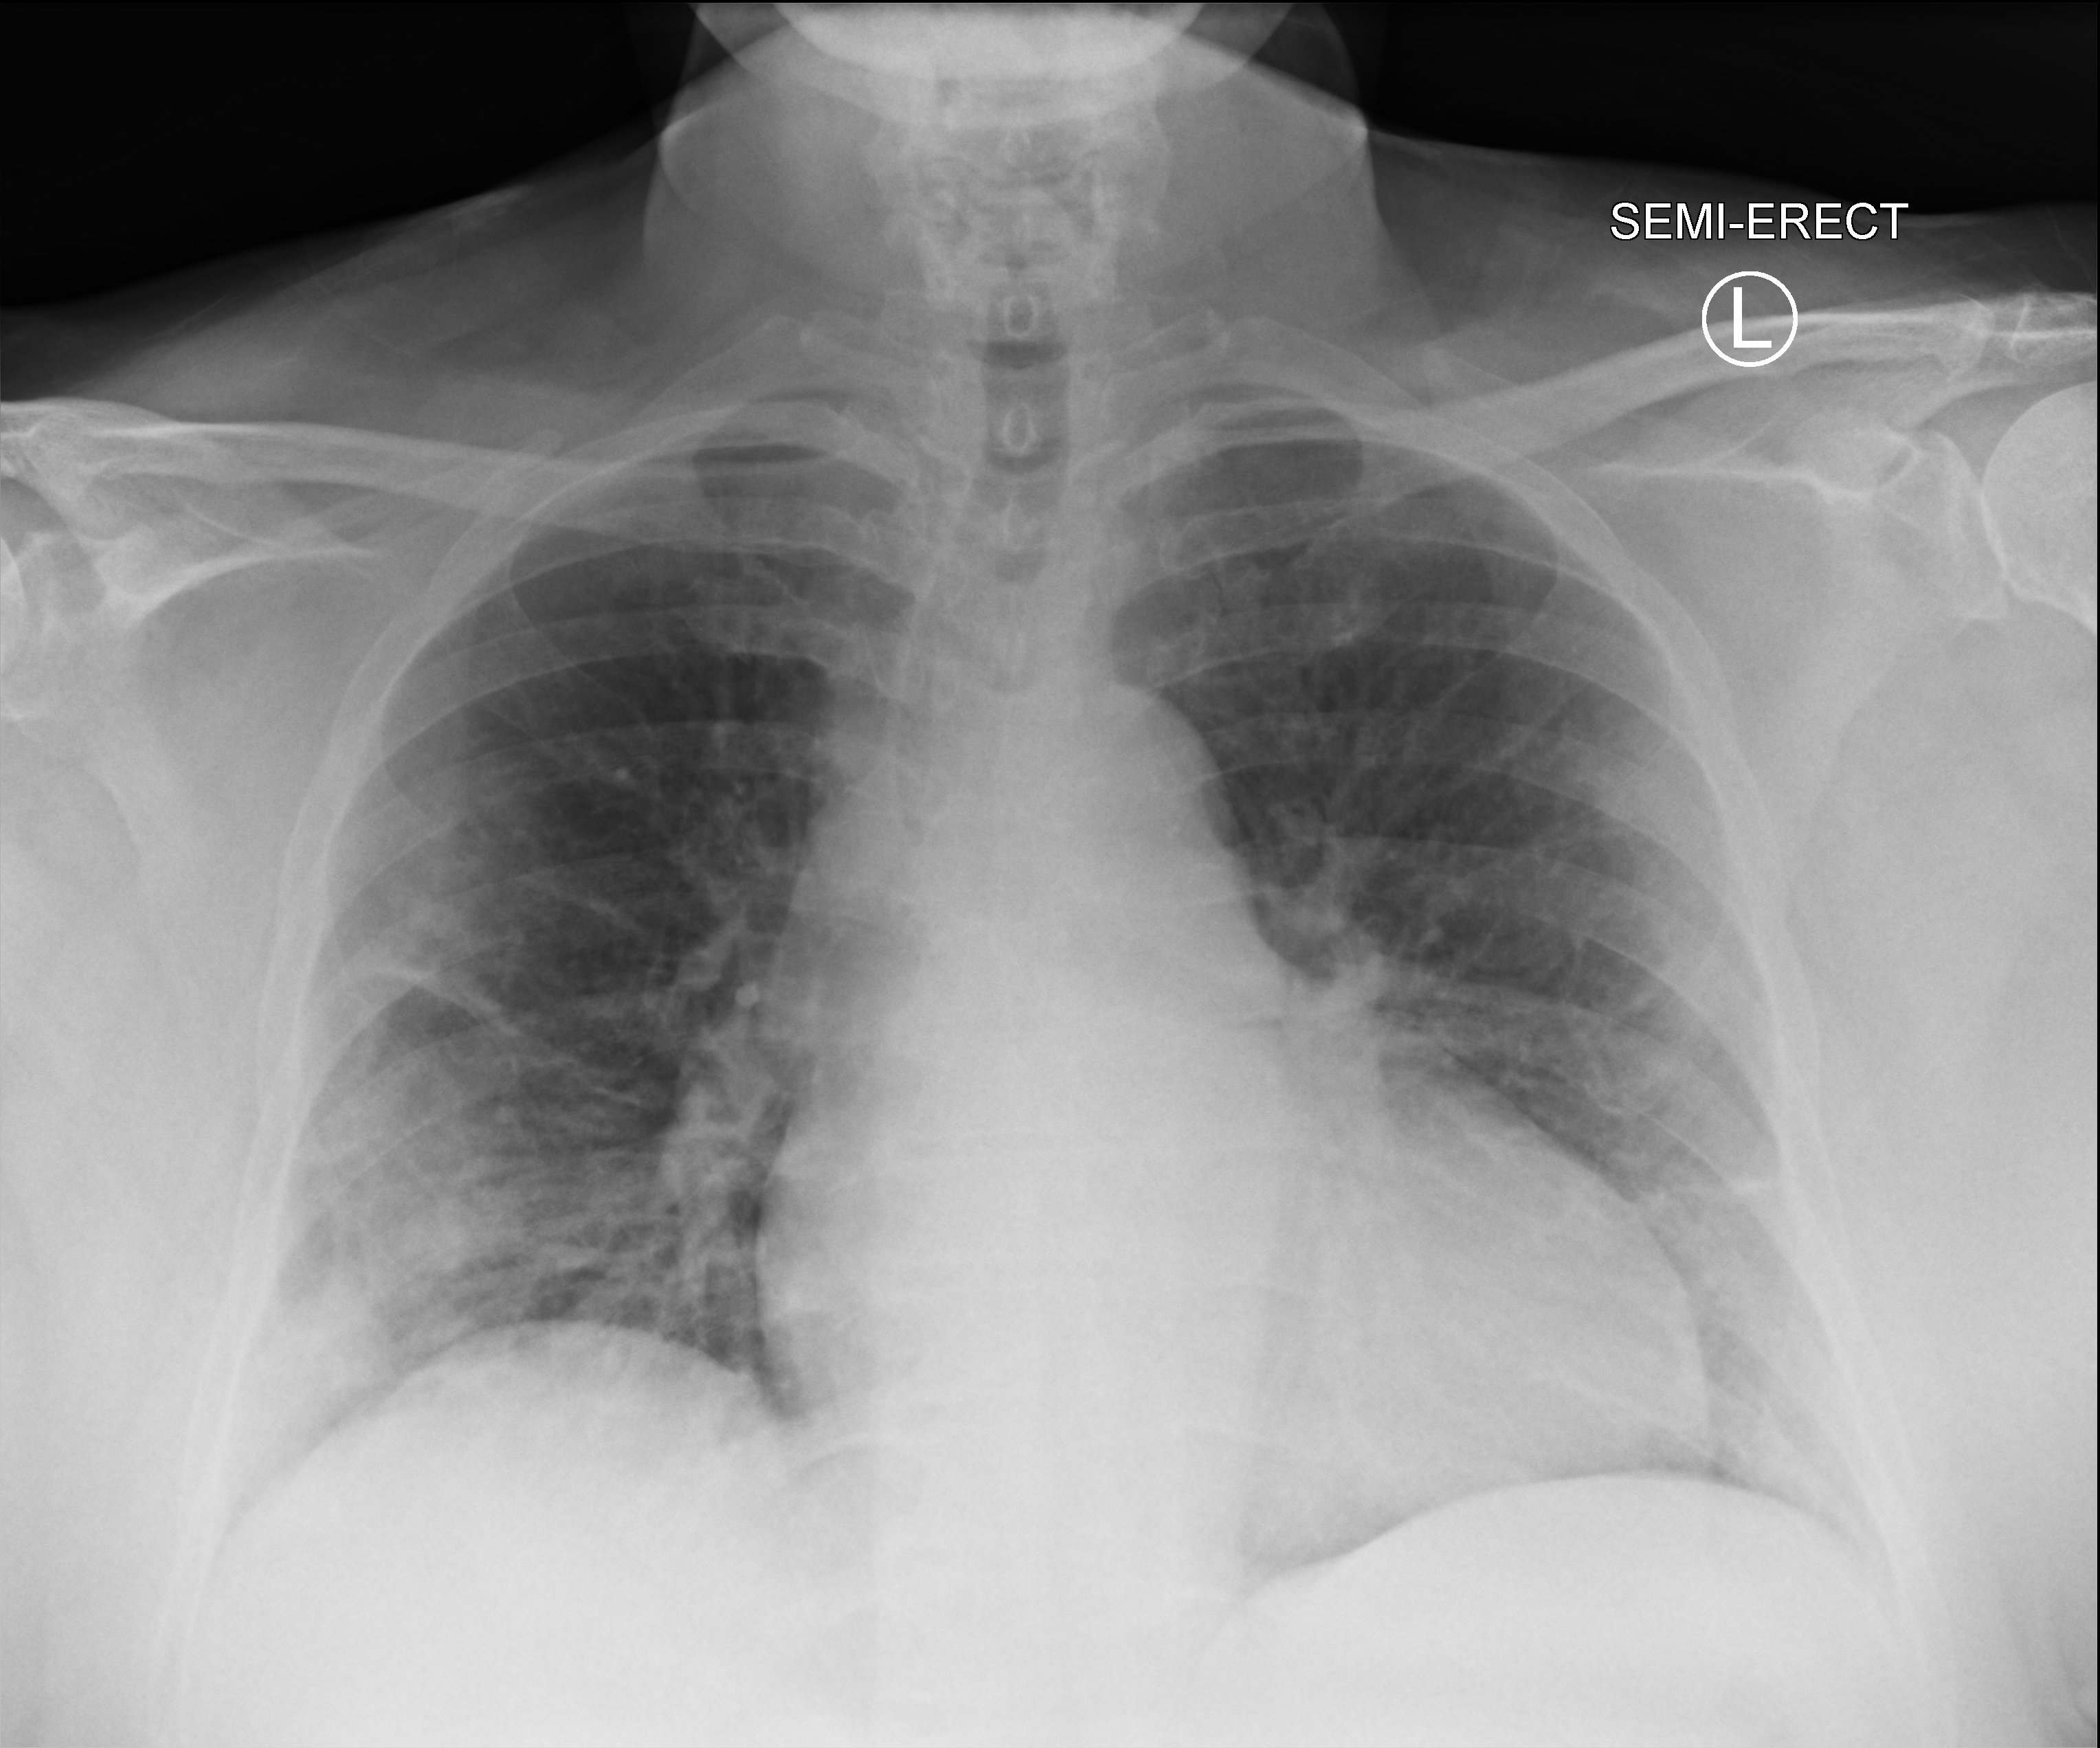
Frontal chest film.
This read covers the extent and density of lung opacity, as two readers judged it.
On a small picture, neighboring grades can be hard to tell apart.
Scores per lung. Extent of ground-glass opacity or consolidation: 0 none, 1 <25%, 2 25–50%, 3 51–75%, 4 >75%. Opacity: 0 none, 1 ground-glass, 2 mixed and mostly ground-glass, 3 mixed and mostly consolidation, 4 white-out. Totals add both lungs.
Reader 1: extent right 3, left 3 (total 6); opacity right 2, left 2 (total 4).
Reader 2: extent right 3, left 3 (total 6); opacity right 2, left 2 (total 4).